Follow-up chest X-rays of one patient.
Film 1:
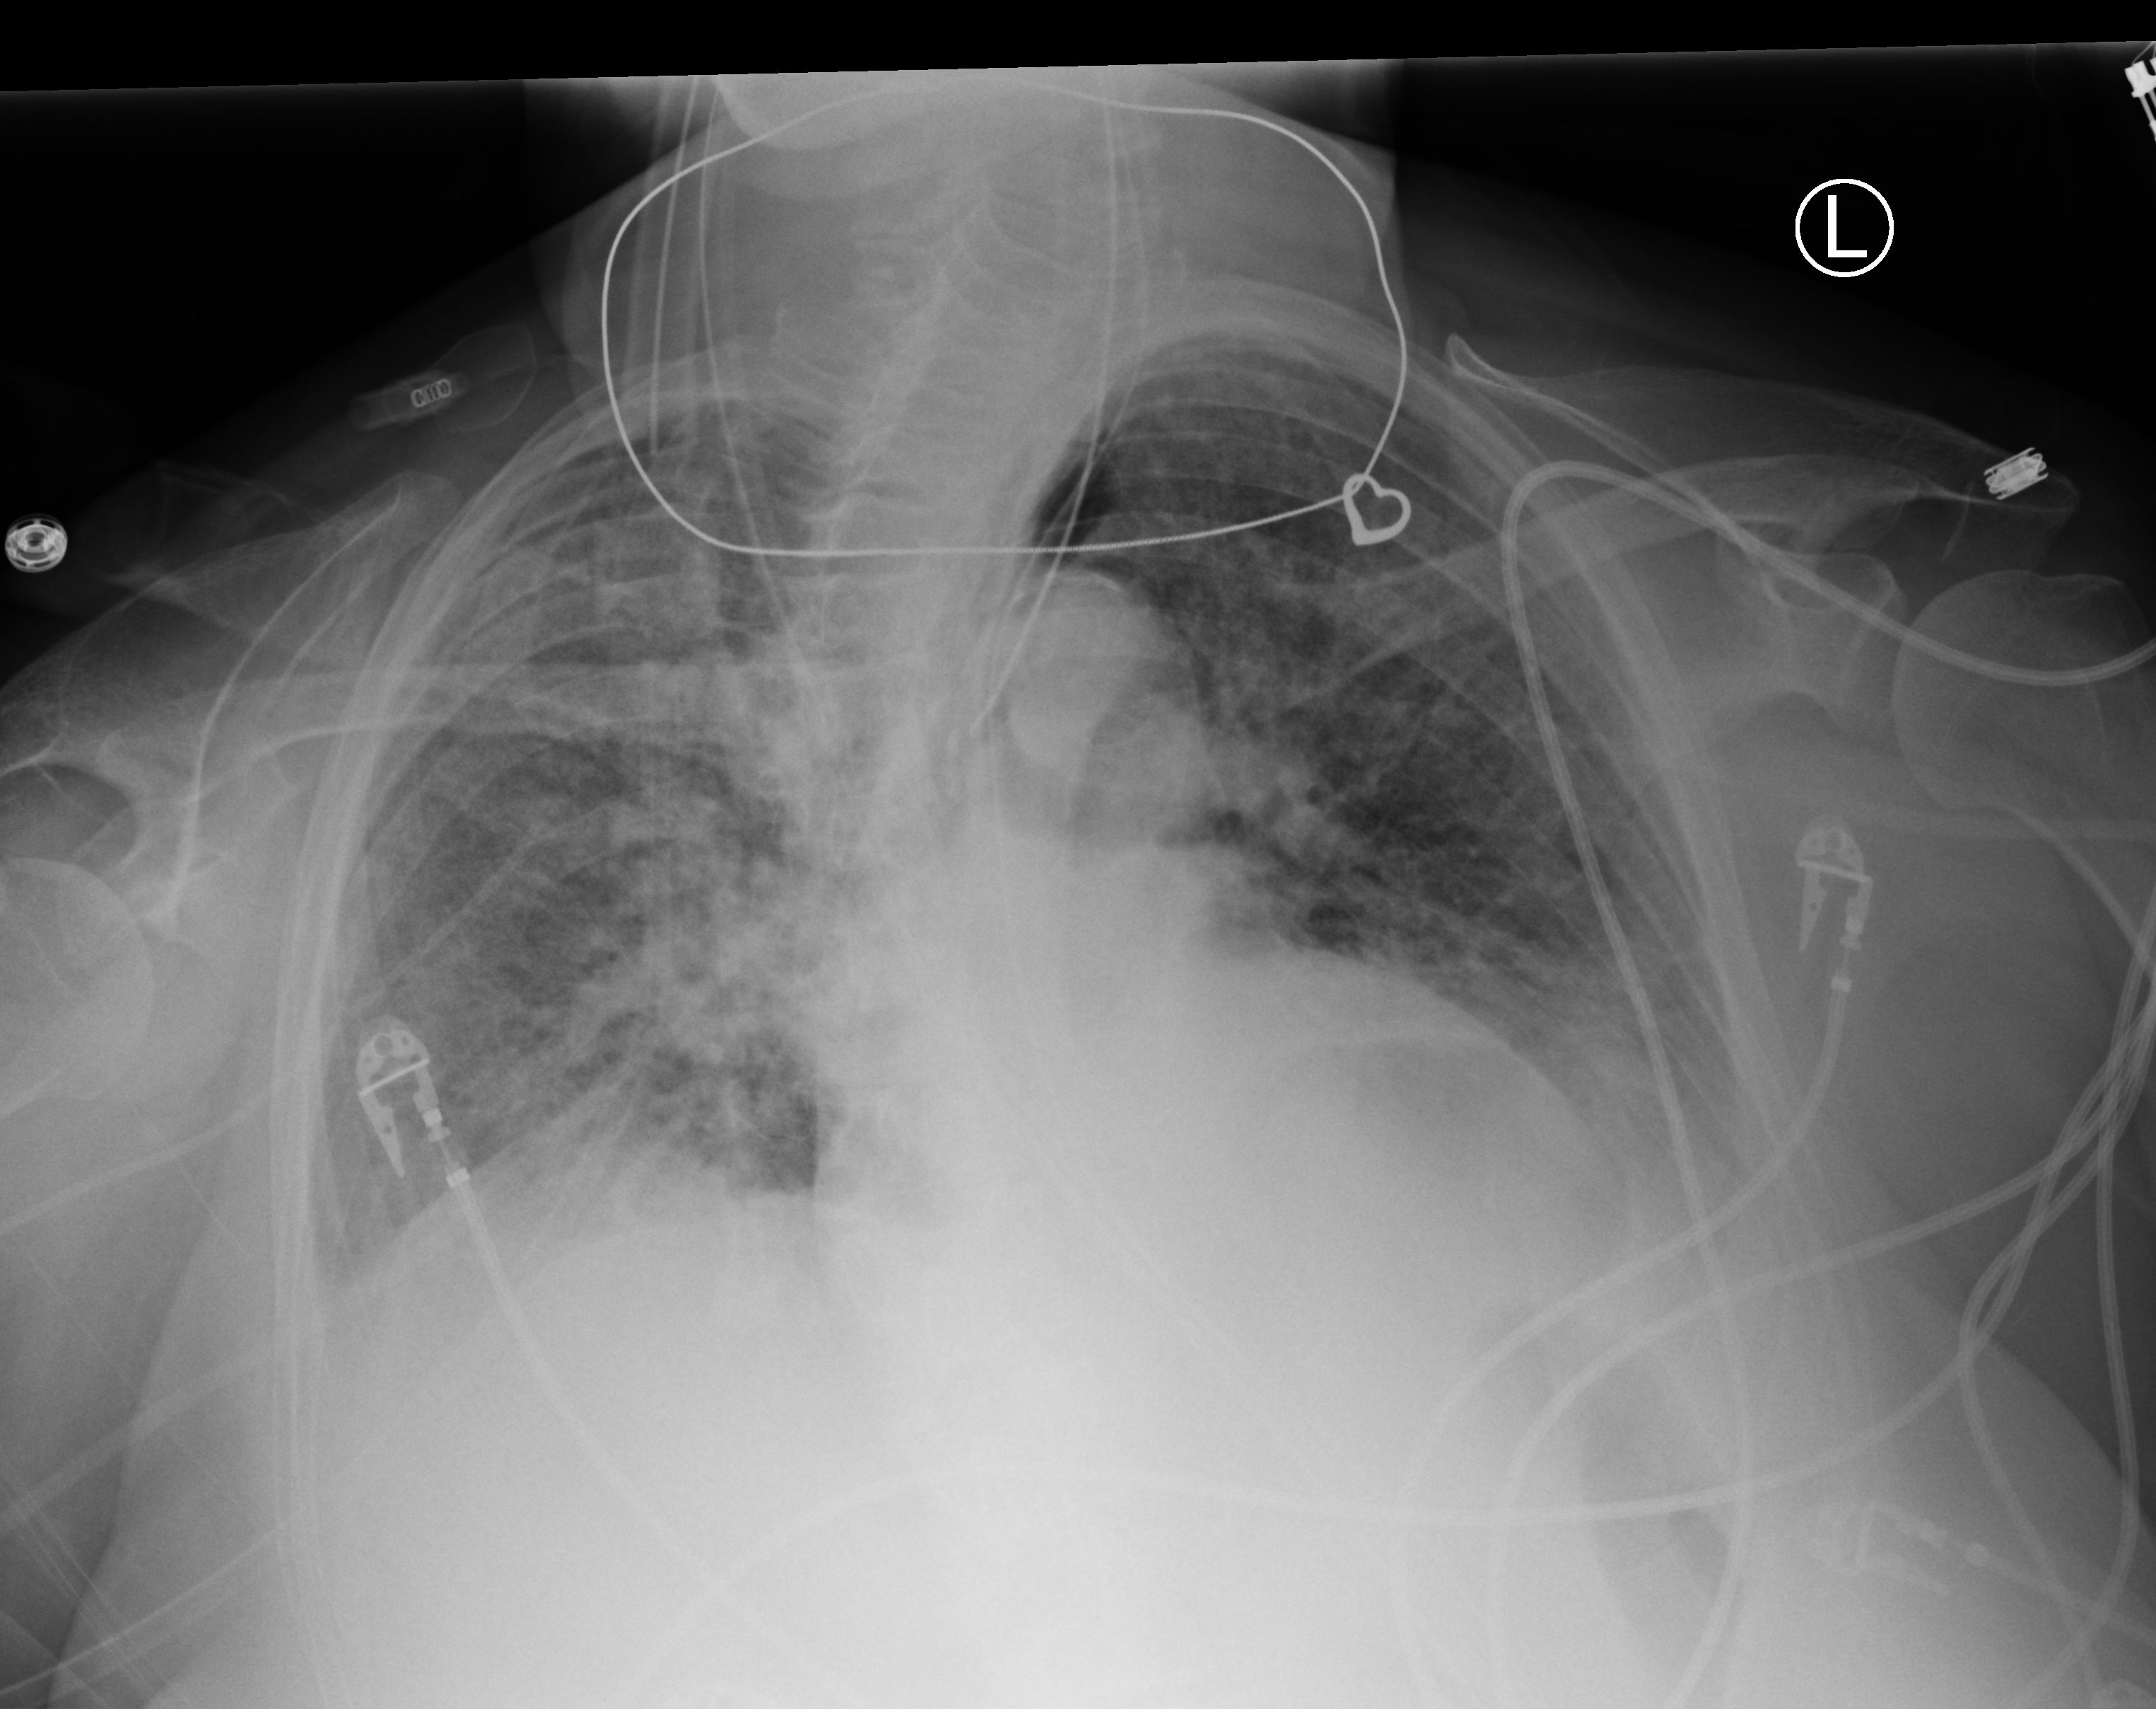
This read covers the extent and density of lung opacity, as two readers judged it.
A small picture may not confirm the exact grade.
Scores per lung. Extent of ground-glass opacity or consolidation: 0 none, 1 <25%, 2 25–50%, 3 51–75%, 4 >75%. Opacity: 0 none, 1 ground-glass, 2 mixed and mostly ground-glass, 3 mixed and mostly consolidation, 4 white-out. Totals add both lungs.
Reader 1: extent right 4, left 3 (total 7); opacity right 1, left 1 (total 2).
Reader 2: extent right 4, left 4 (total 8); opacity right 2, left 2 (total 4).
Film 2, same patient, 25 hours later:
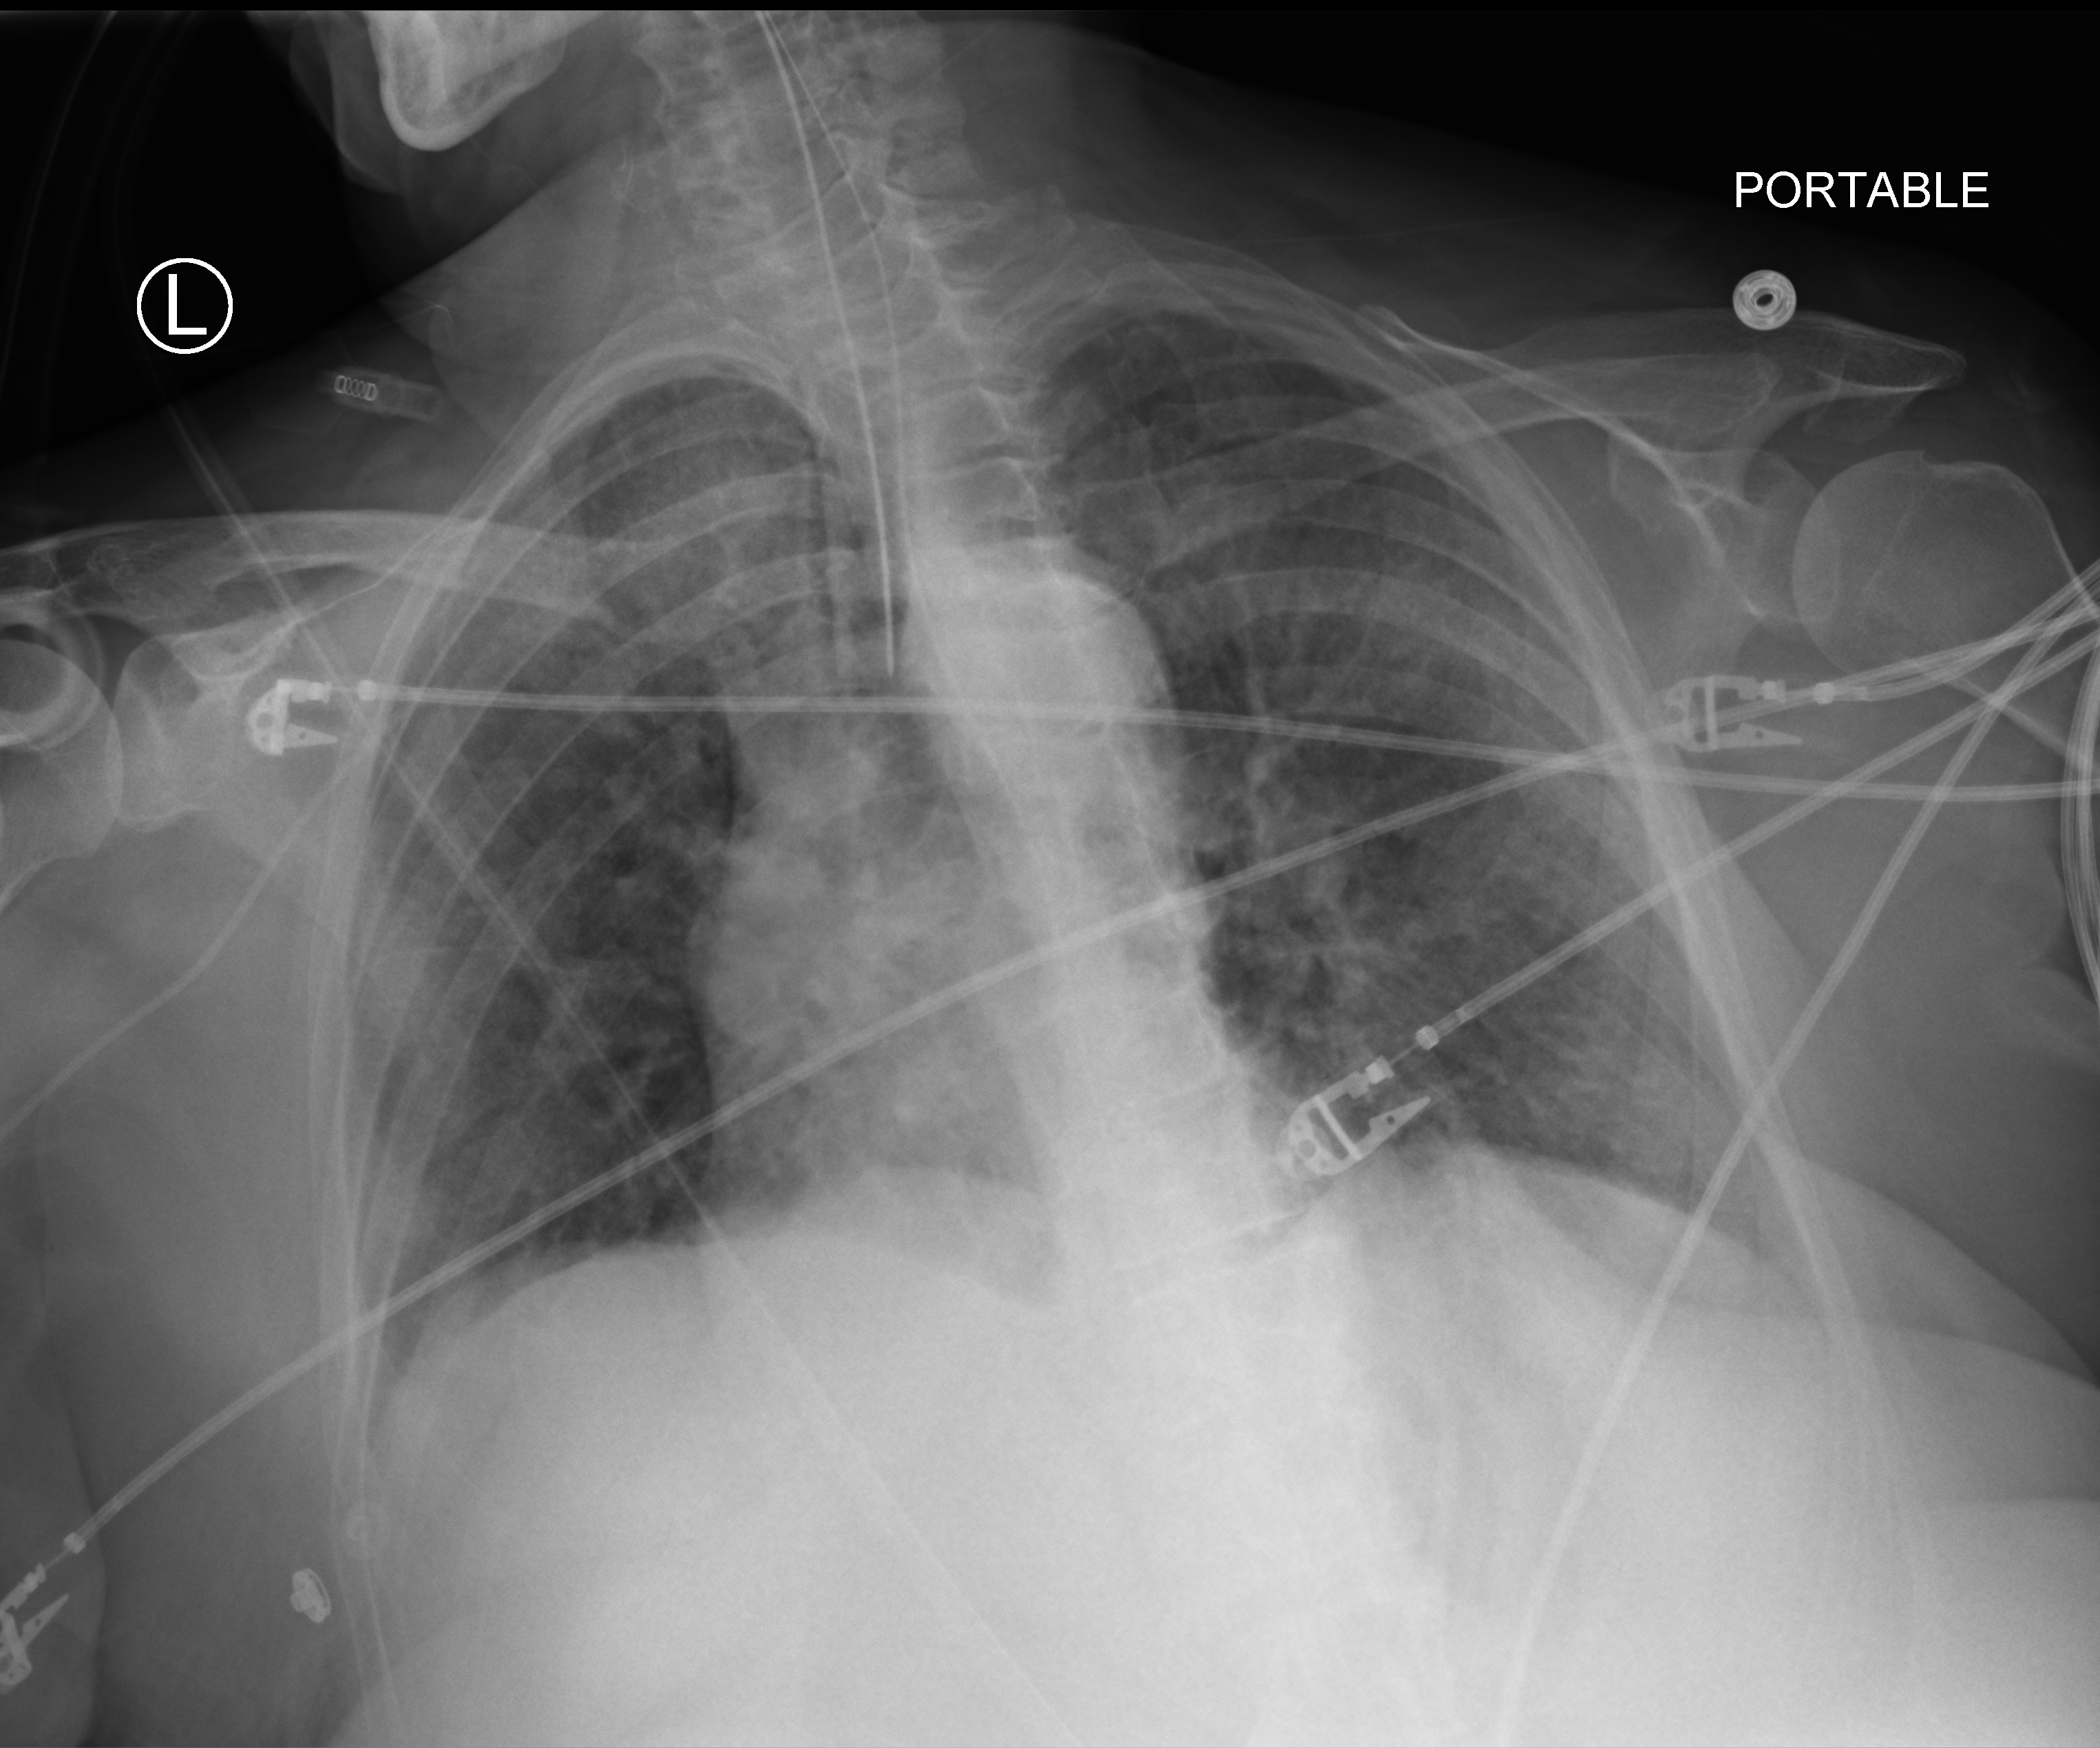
Reader 1: extent right 3, left 2 (total 5); opacity right 1, left 1 (total 2).
Reader 2: extent right 3, left 2 (total 5); opacity right 1, left 1 (total 2).
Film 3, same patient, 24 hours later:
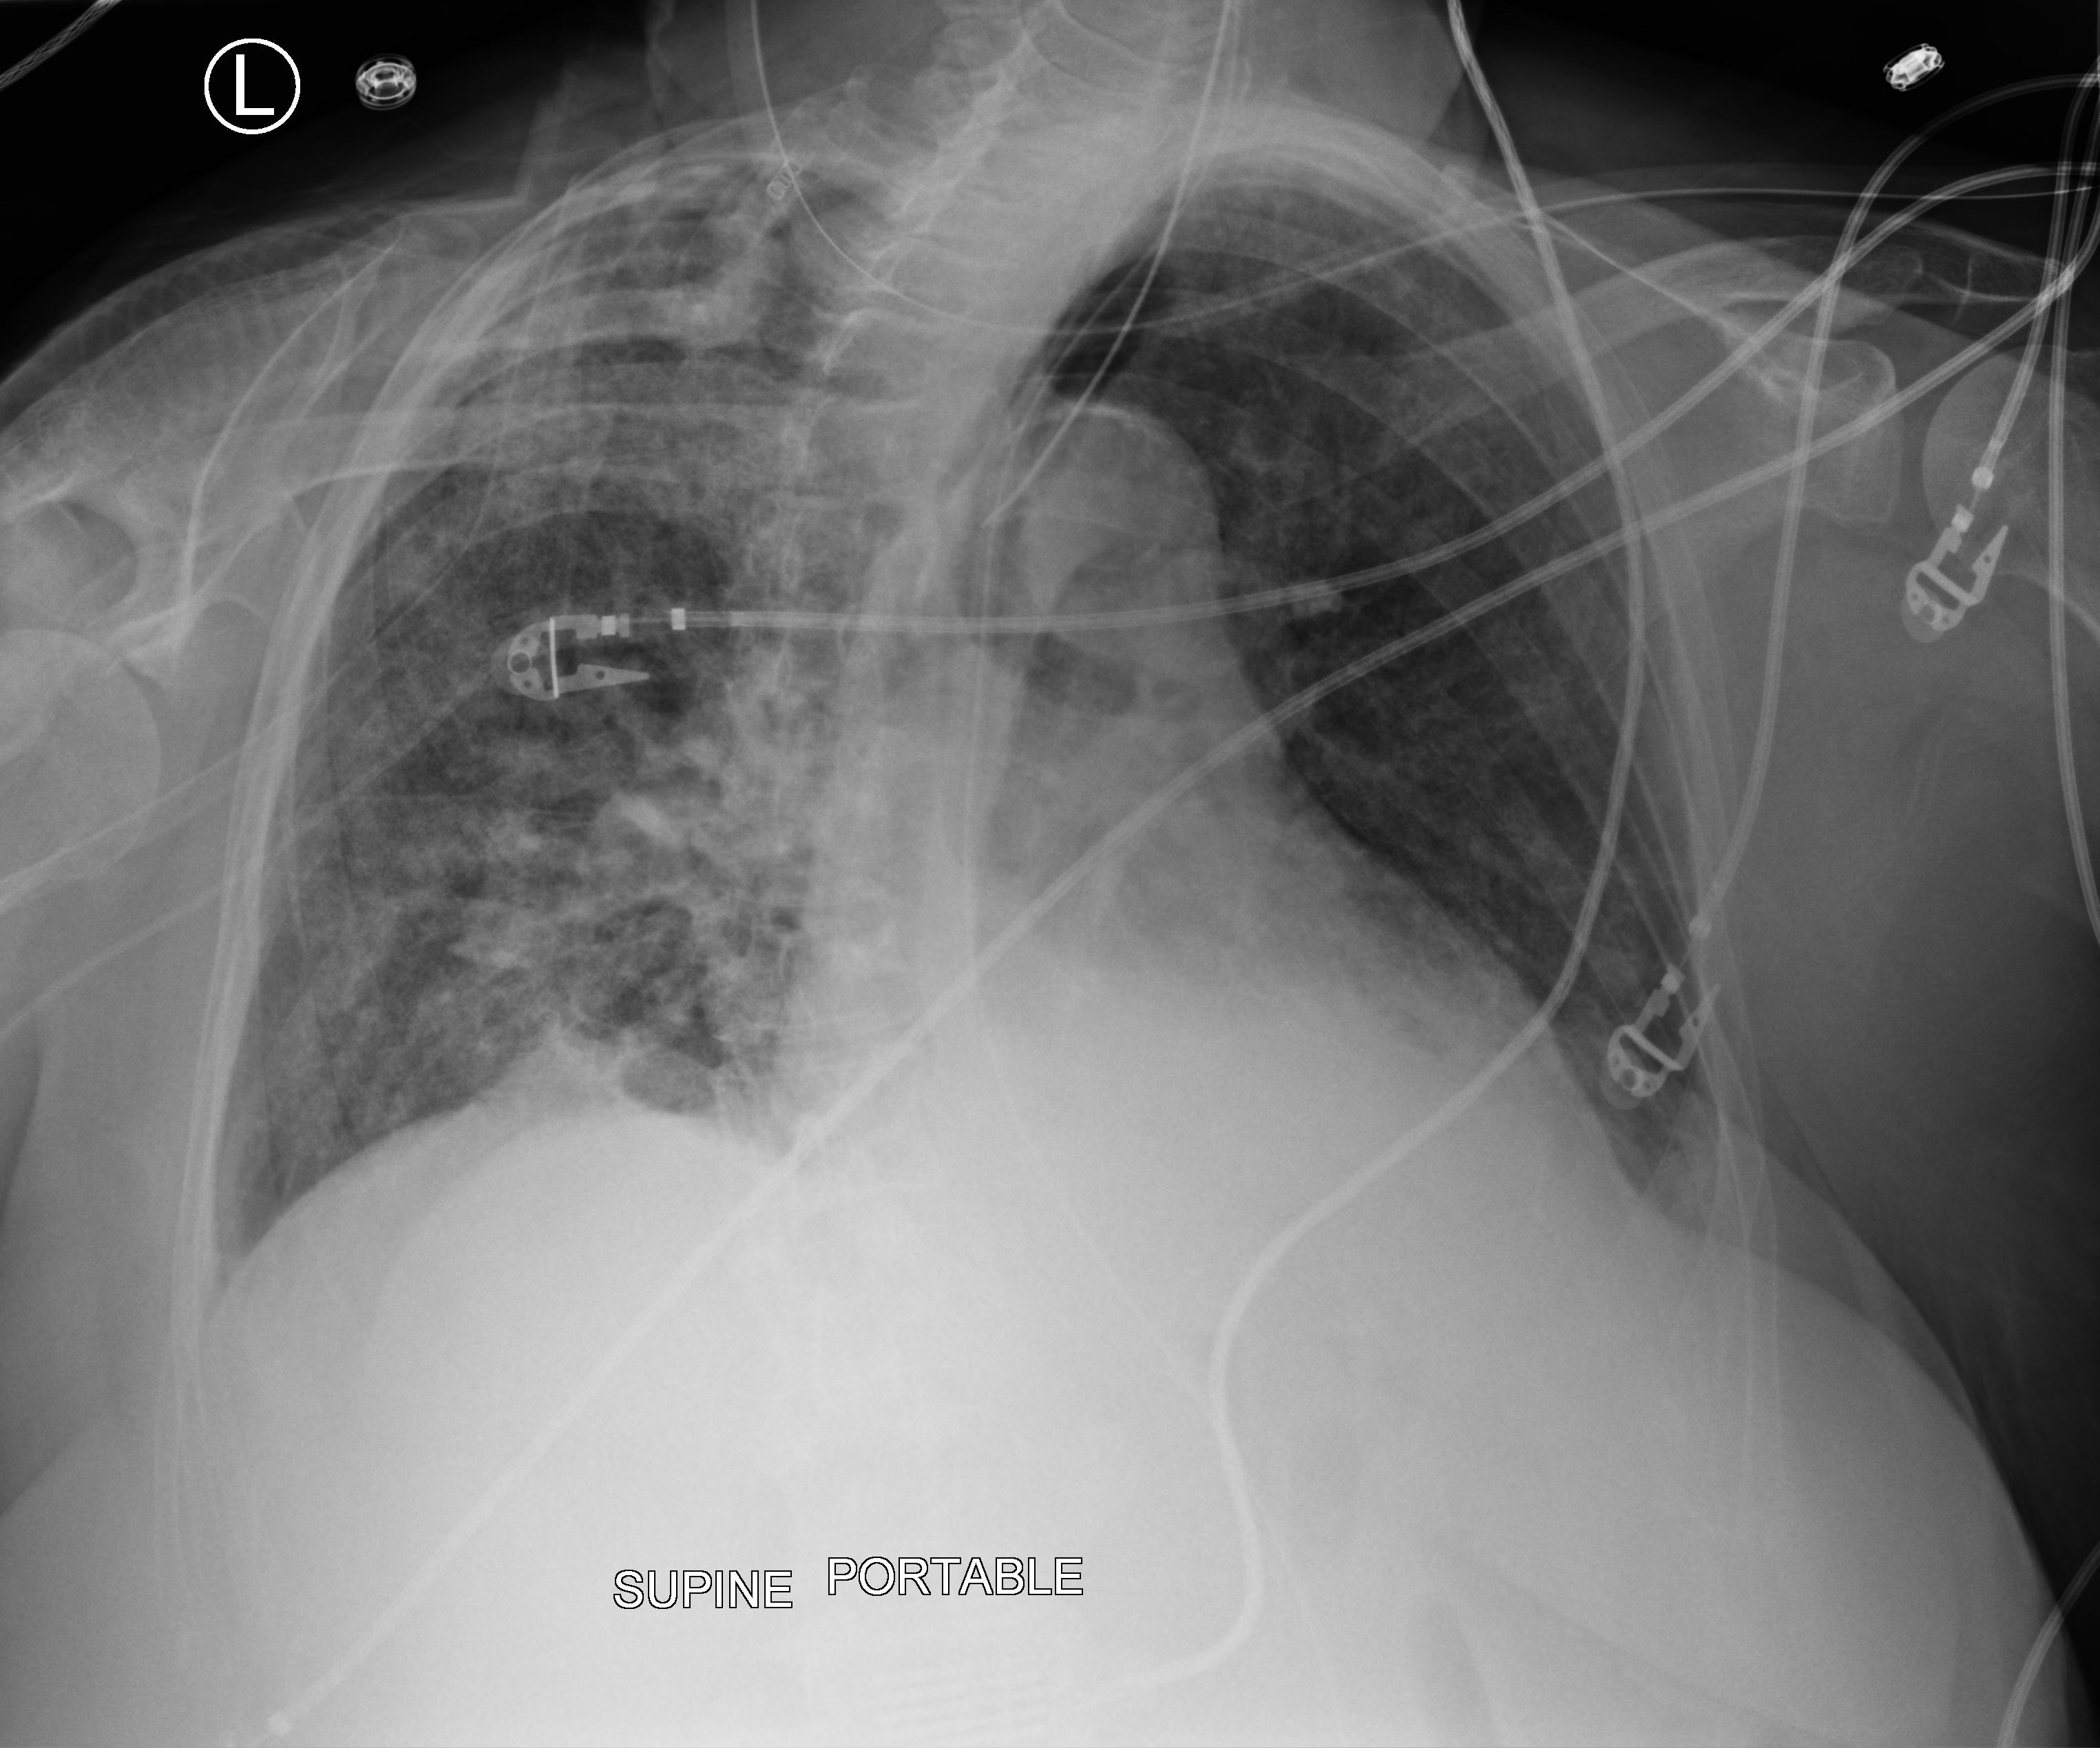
Reader 1: extent right 4, left 1 (total 5); opacity right 2, left 2 (total 4).
Reader 2: extent right 4, left 1 (total 5); opacity right 2, left 2 (total 4).
Note: markedly rotated film.
From the first film to the last, mean total extent fell from 7.5 to 5 of 8.